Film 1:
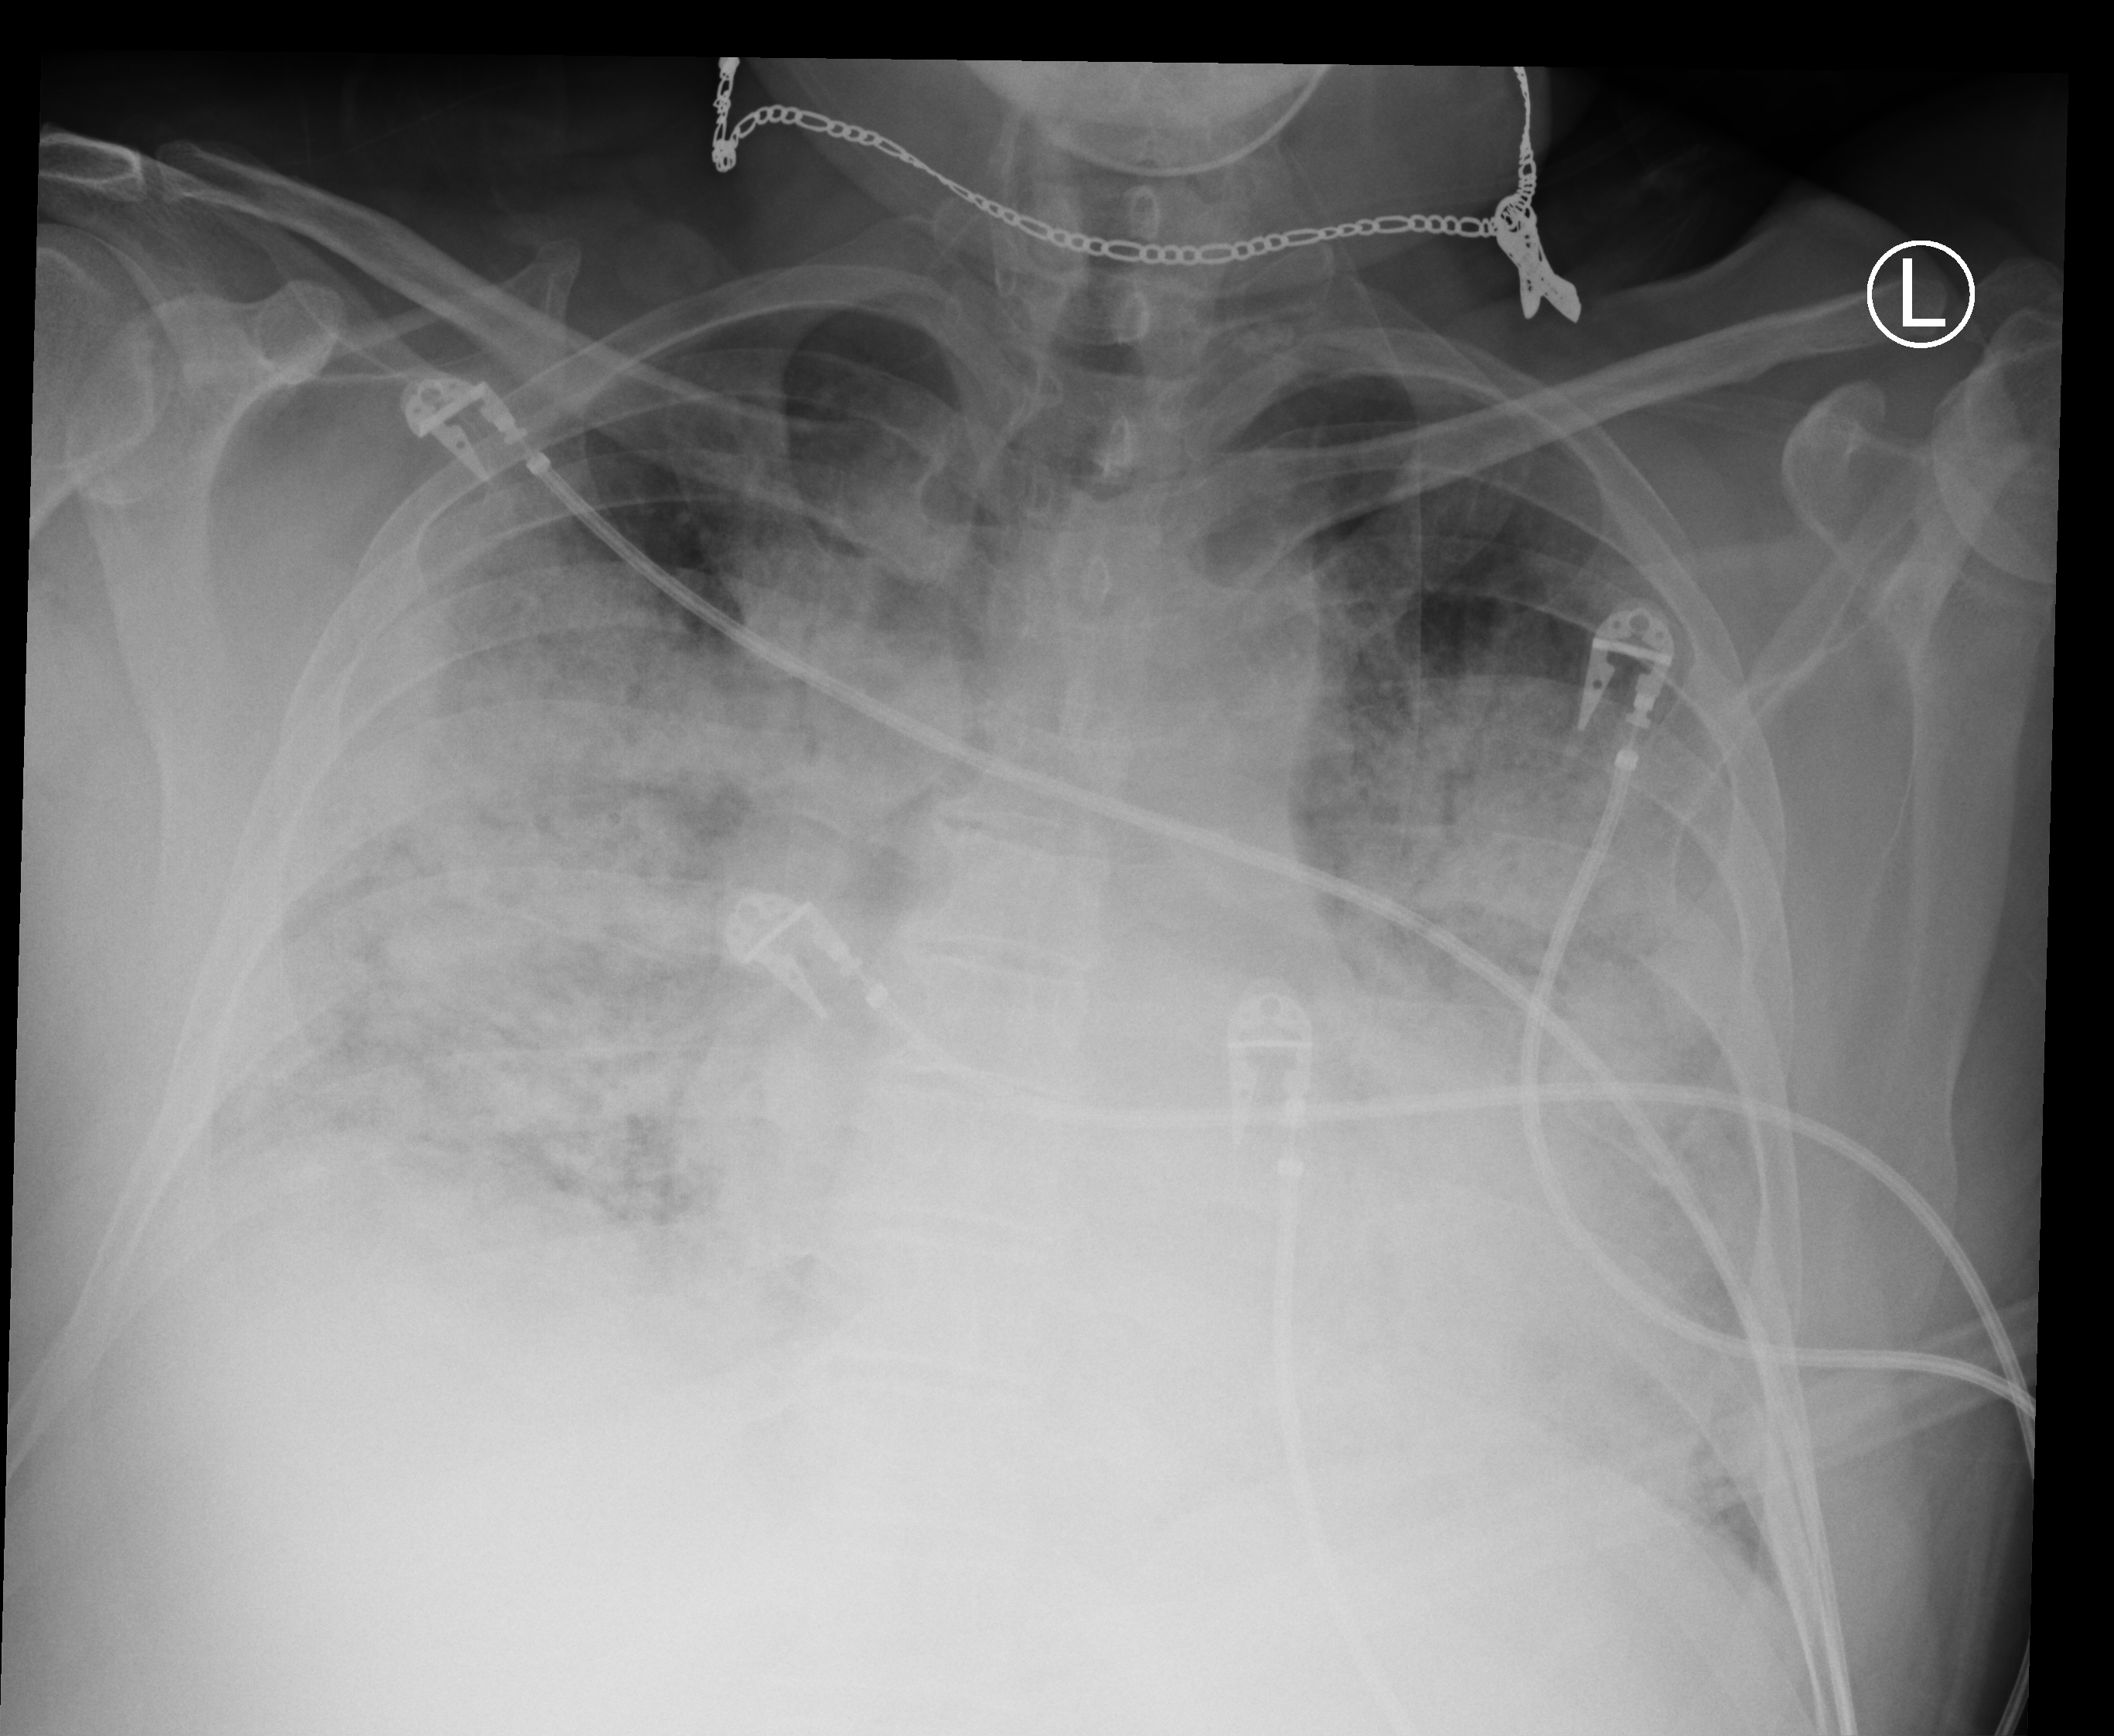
Frontal chest film.
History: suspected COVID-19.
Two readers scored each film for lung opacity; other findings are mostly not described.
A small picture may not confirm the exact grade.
Right lung: one reader saw mixed opacity, mostly consolidation, involving over 75%; the other saw the densest grade of opacity (grade 4, white-out), involving 51–75%. Left lung: one reader saw mixed opacity, mostly consolidation, involving over 75%; the other saw the densest grade of opacity (grade 4, white-out), involving 51–75%.
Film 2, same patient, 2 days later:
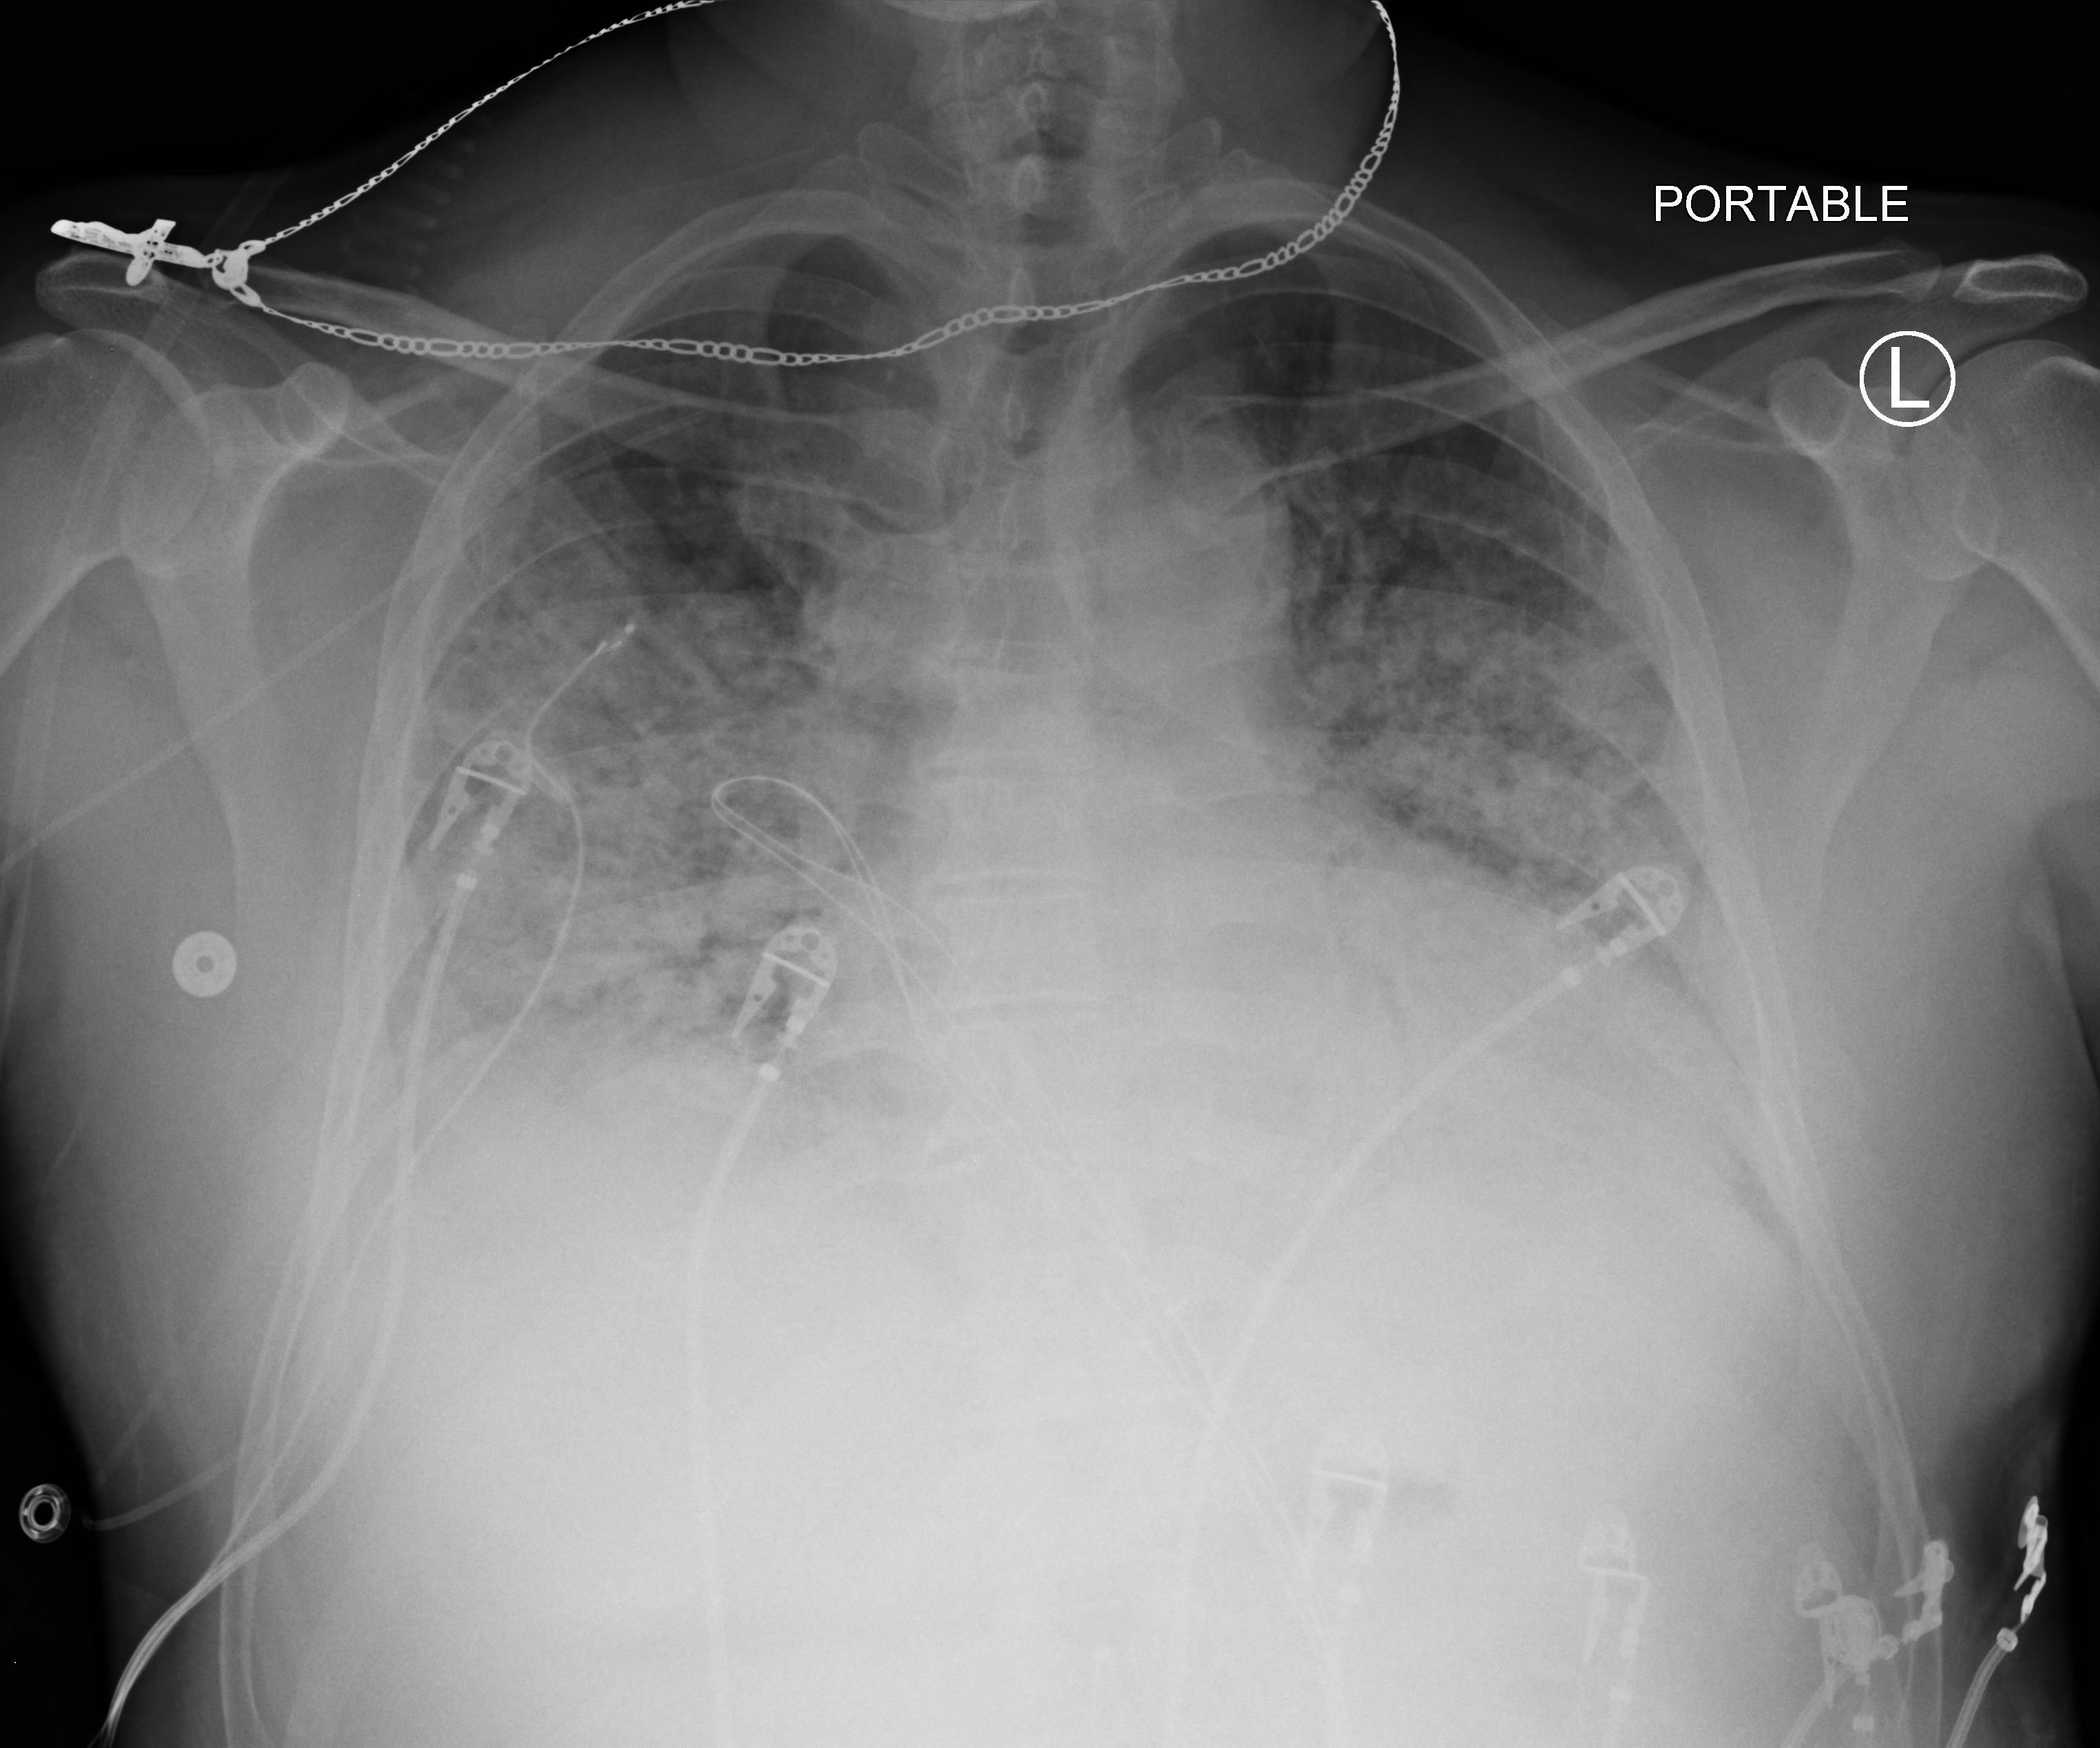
Right lung: mixed opacity, mostly consolidation, involving 51–100% (readers differ). Left lung: mixed opacity, mostly consolidation, involving 51–100% (readers differ).
Mean total extent is 7 of 8 on both the first and the last film.